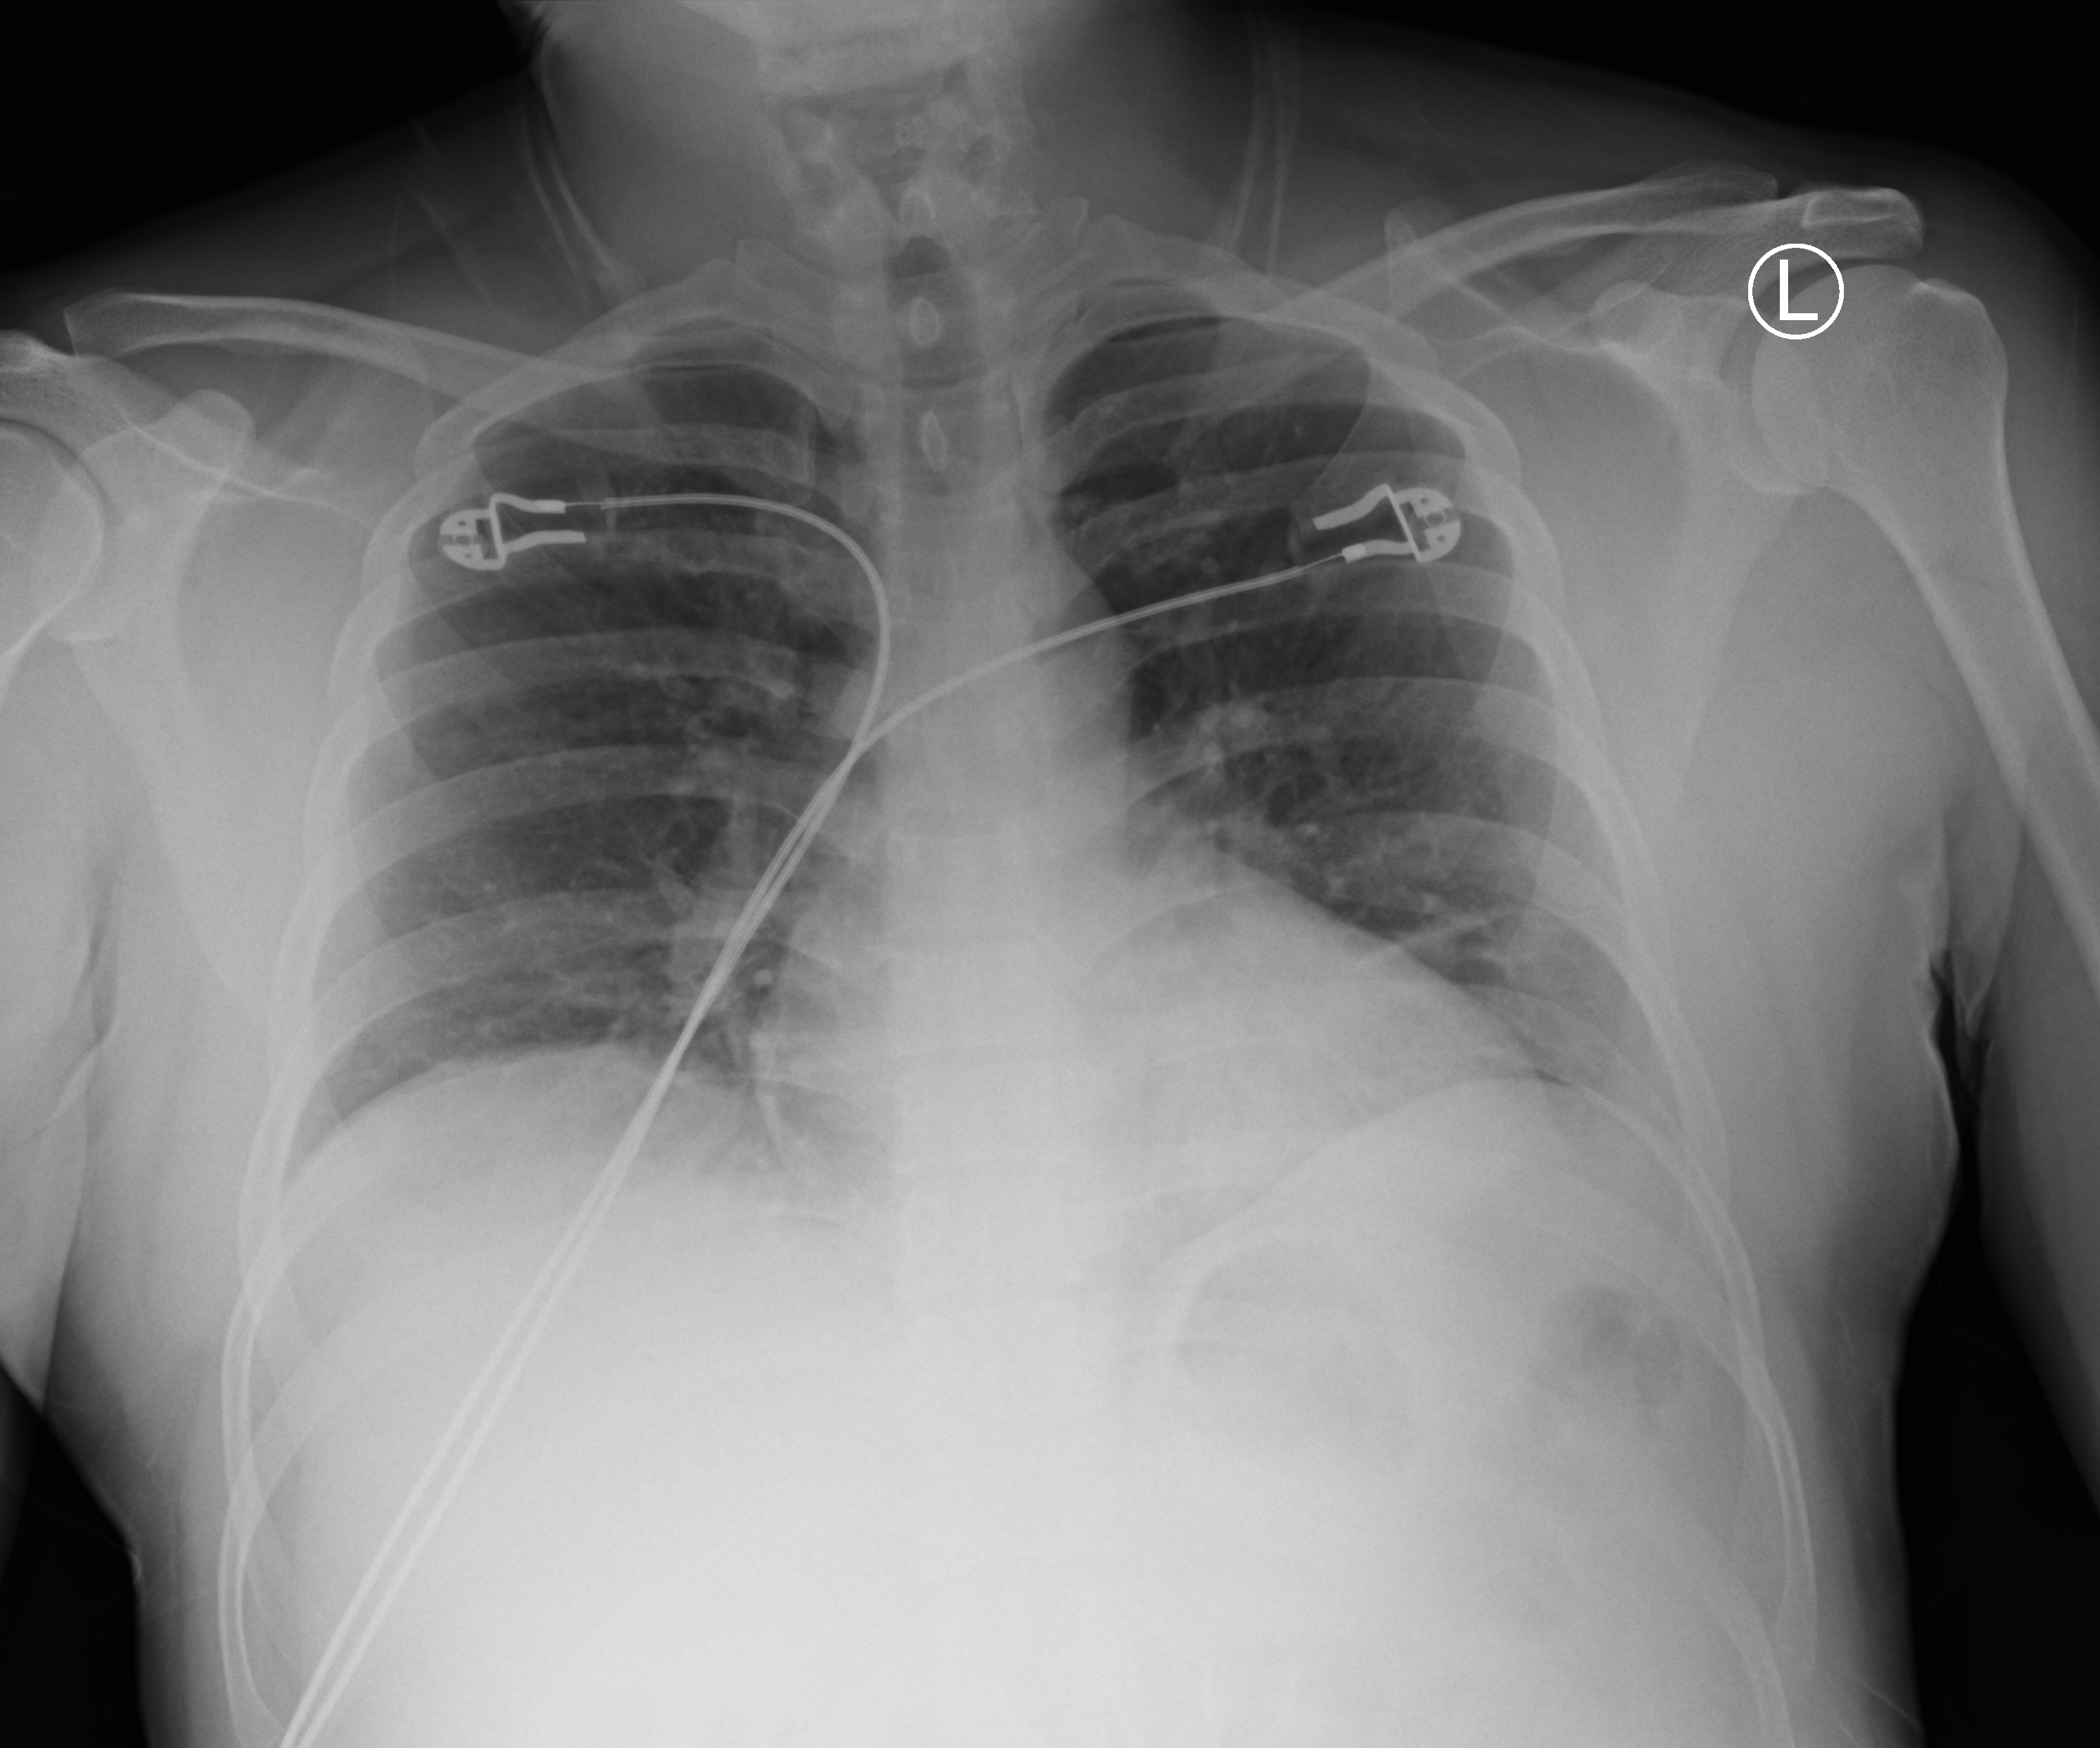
Chest X-ray, frontal view.
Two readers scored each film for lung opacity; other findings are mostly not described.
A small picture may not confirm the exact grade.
Right lung: clear to one reader; ground-glass opacity involving under 25% to the other. Left lung: clear to one reader; ground-glass opacity involving under 25% to the other.